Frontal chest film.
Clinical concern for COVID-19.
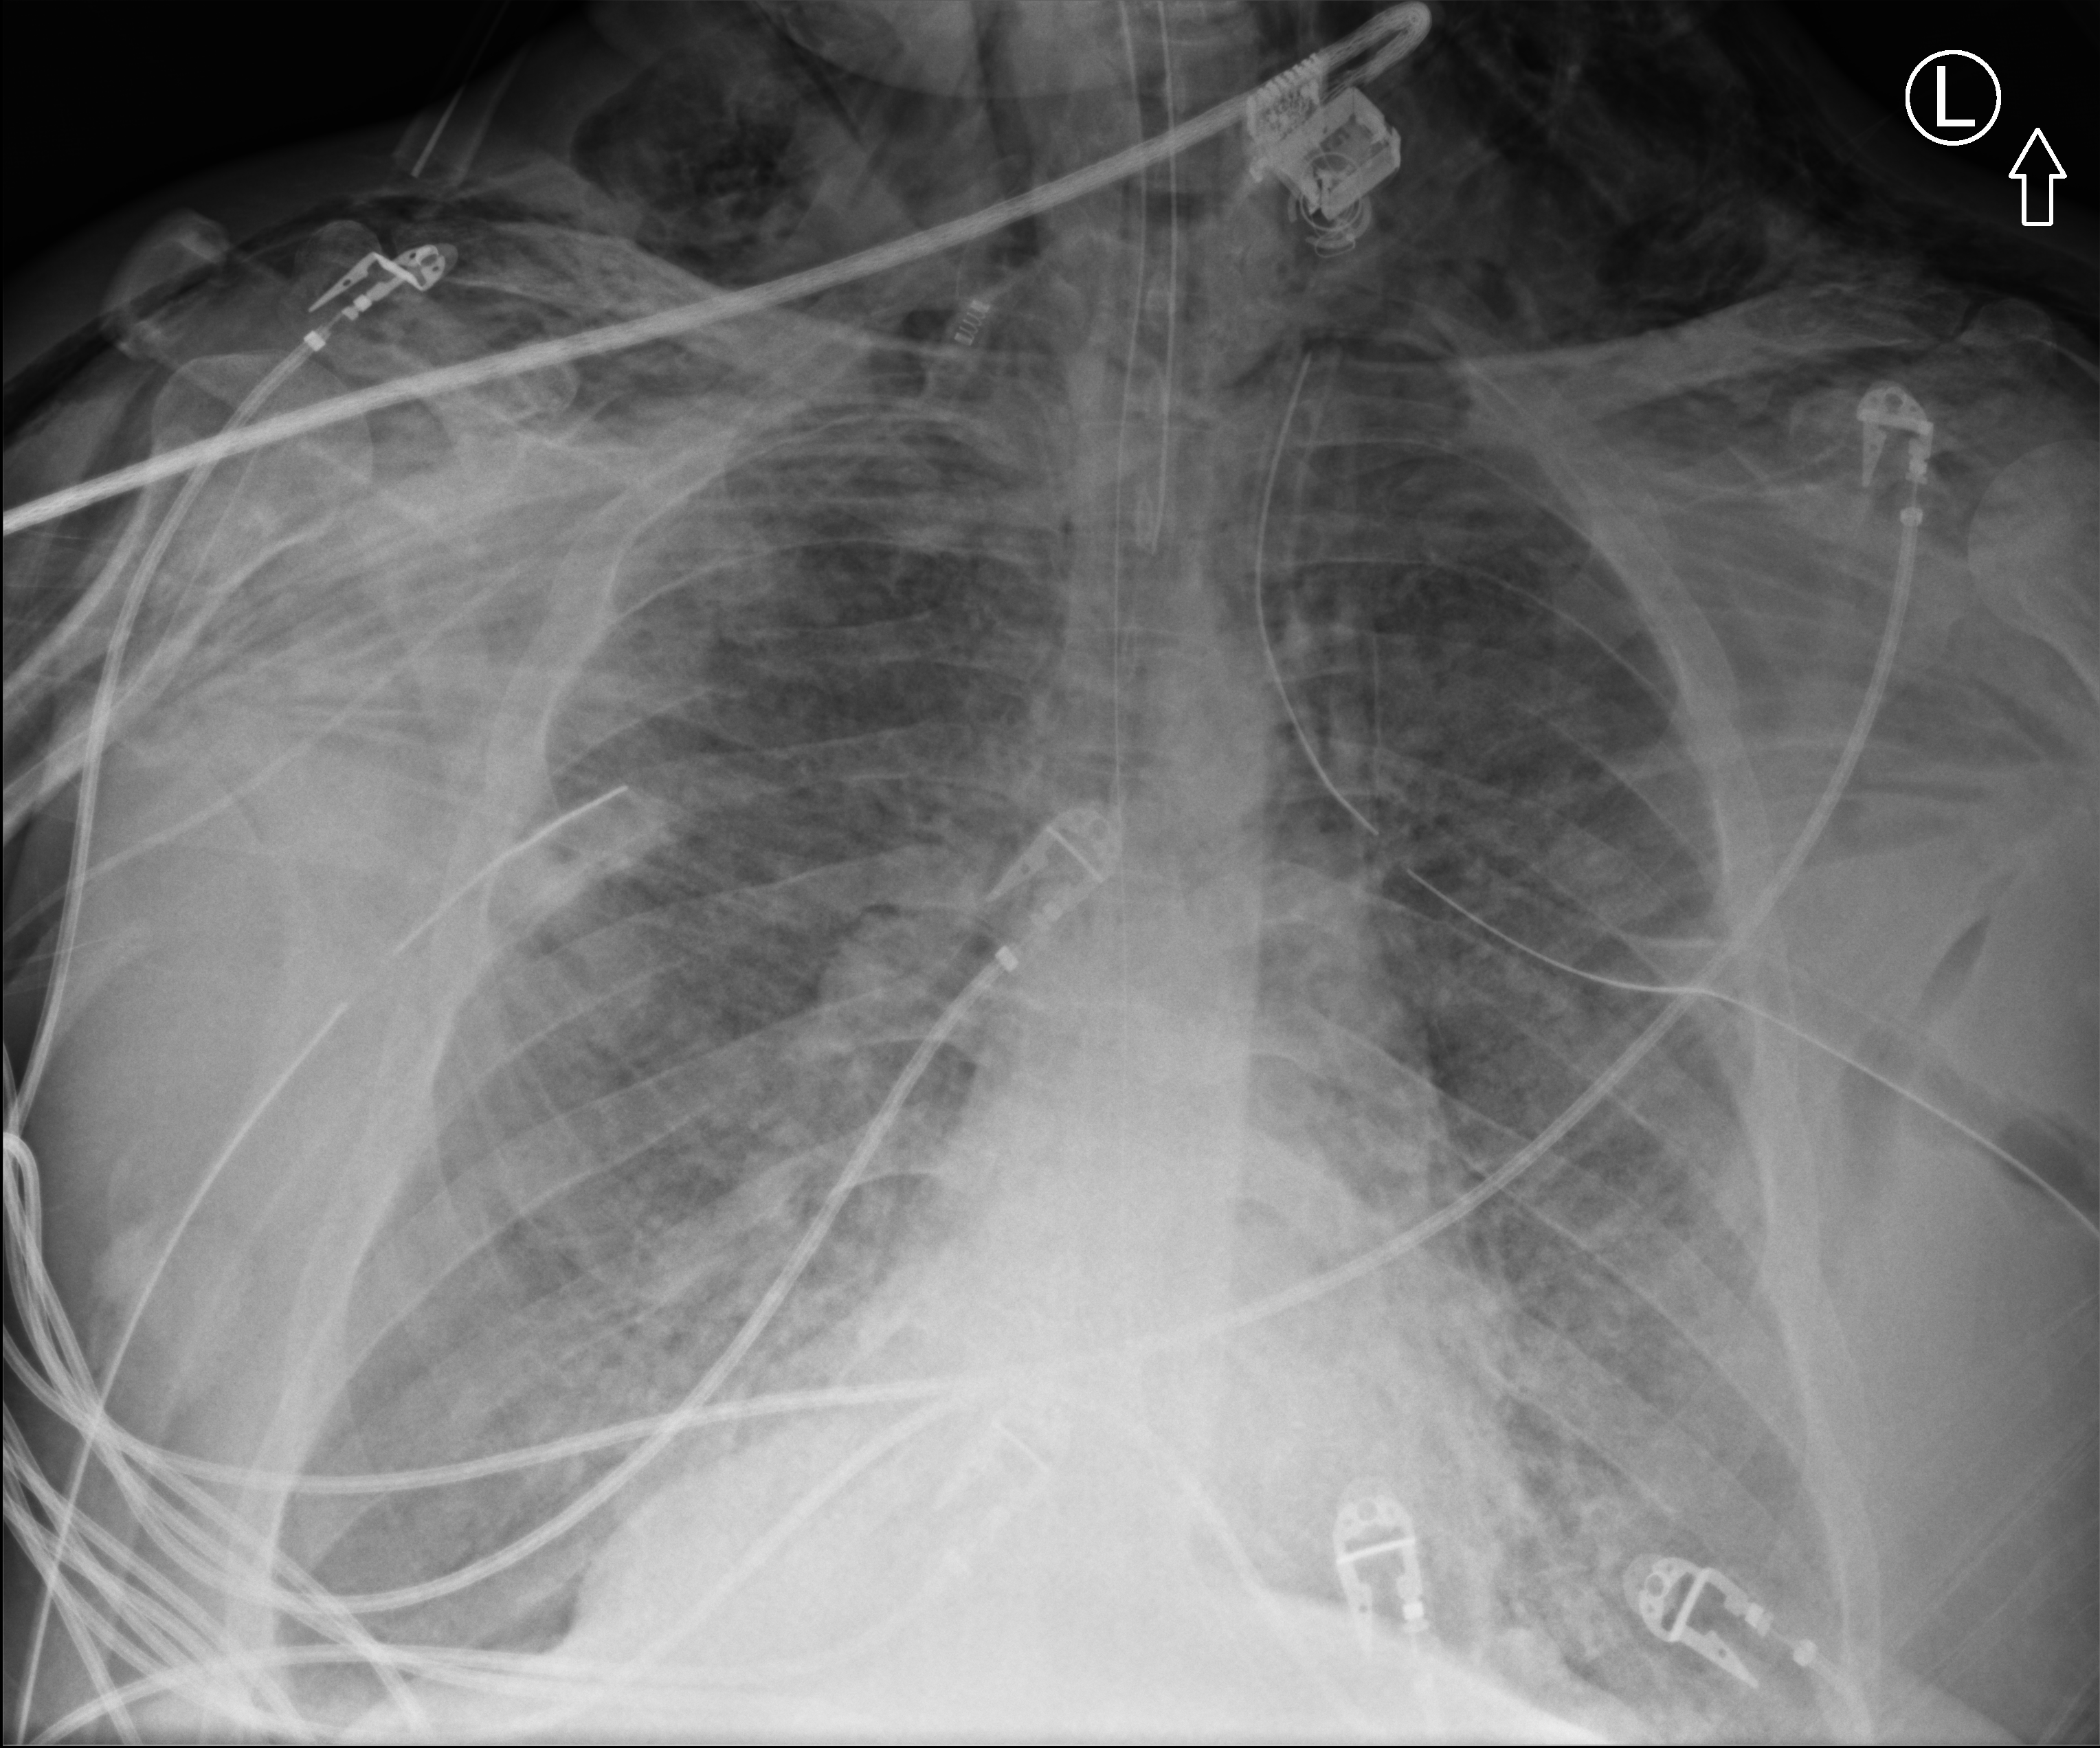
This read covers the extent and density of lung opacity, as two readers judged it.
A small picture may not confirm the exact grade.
Right lung: mixed opacity, mostly ground-glass, involving over 75%. Left lung: mixed opacity, mostly ground-glass, involving over 75%.